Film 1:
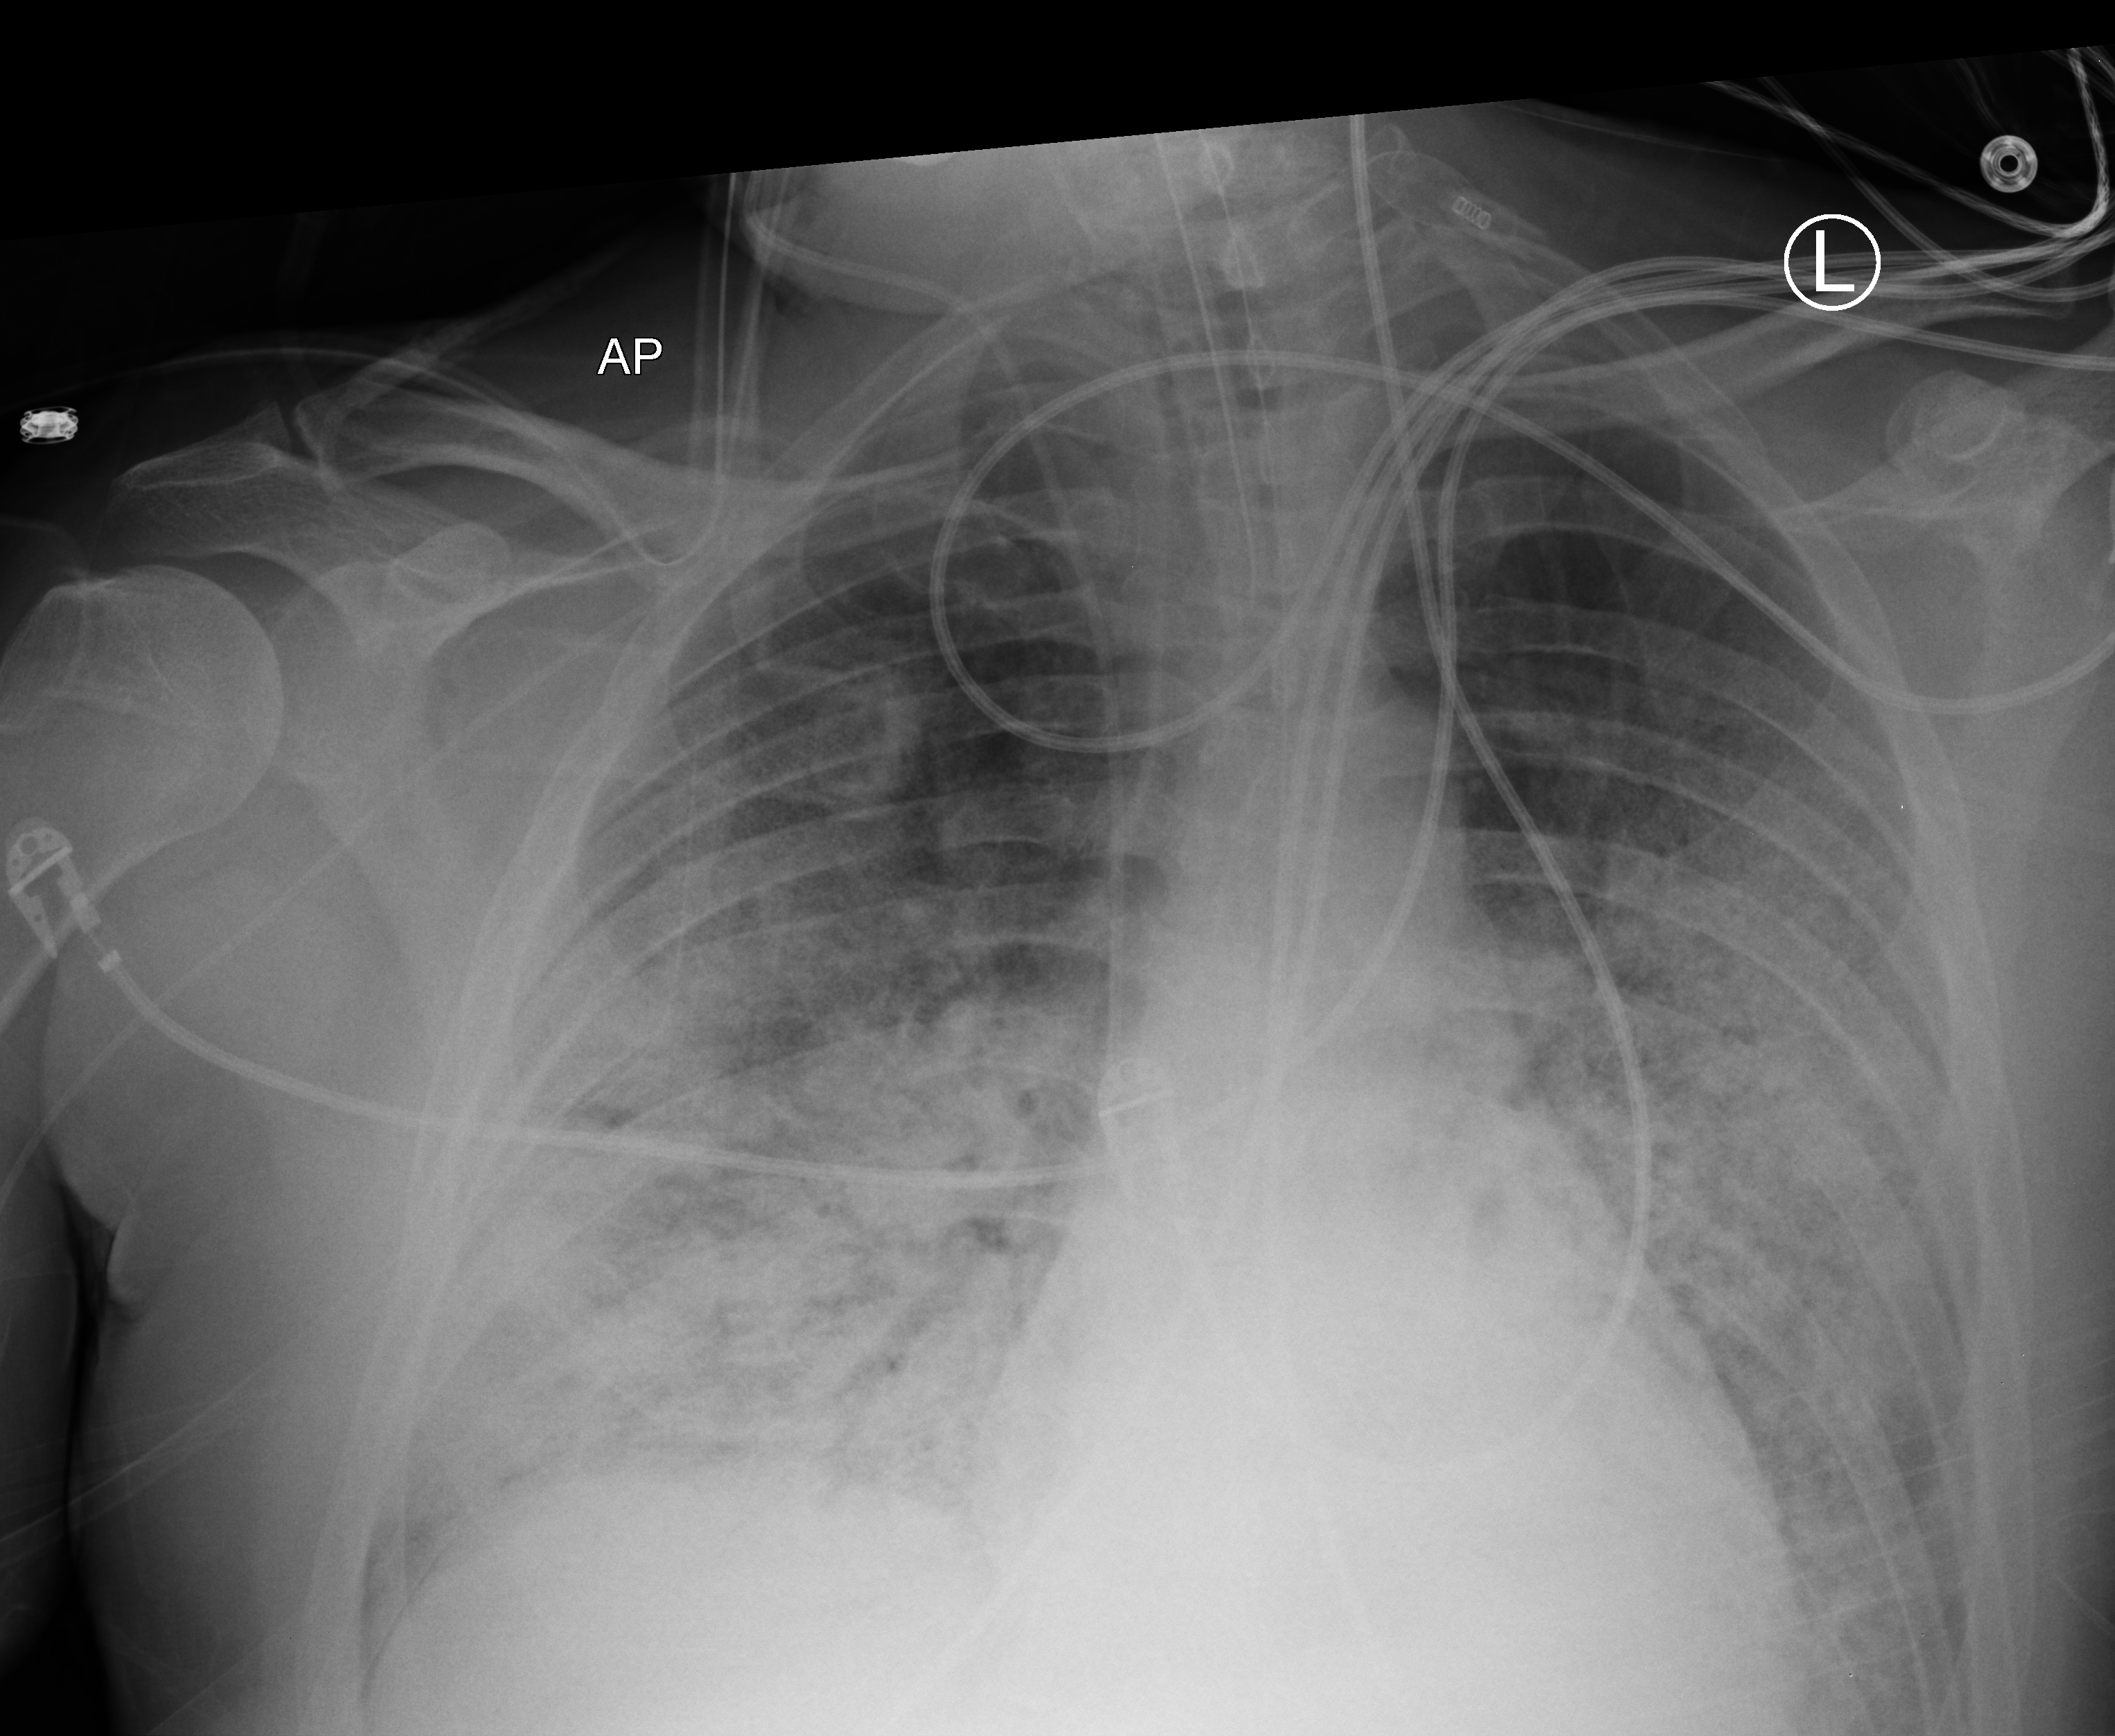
Chest X-ray, frontal view.
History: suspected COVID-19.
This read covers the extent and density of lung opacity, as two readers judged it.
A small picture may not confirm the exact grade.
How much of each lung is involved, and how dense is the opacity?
Right lung: mixed opacity, mostly consolidation, involving 51–100% (readers differ). Left lung: mixed opacity, mostly consolidation, involving 51–100% (readers differ).
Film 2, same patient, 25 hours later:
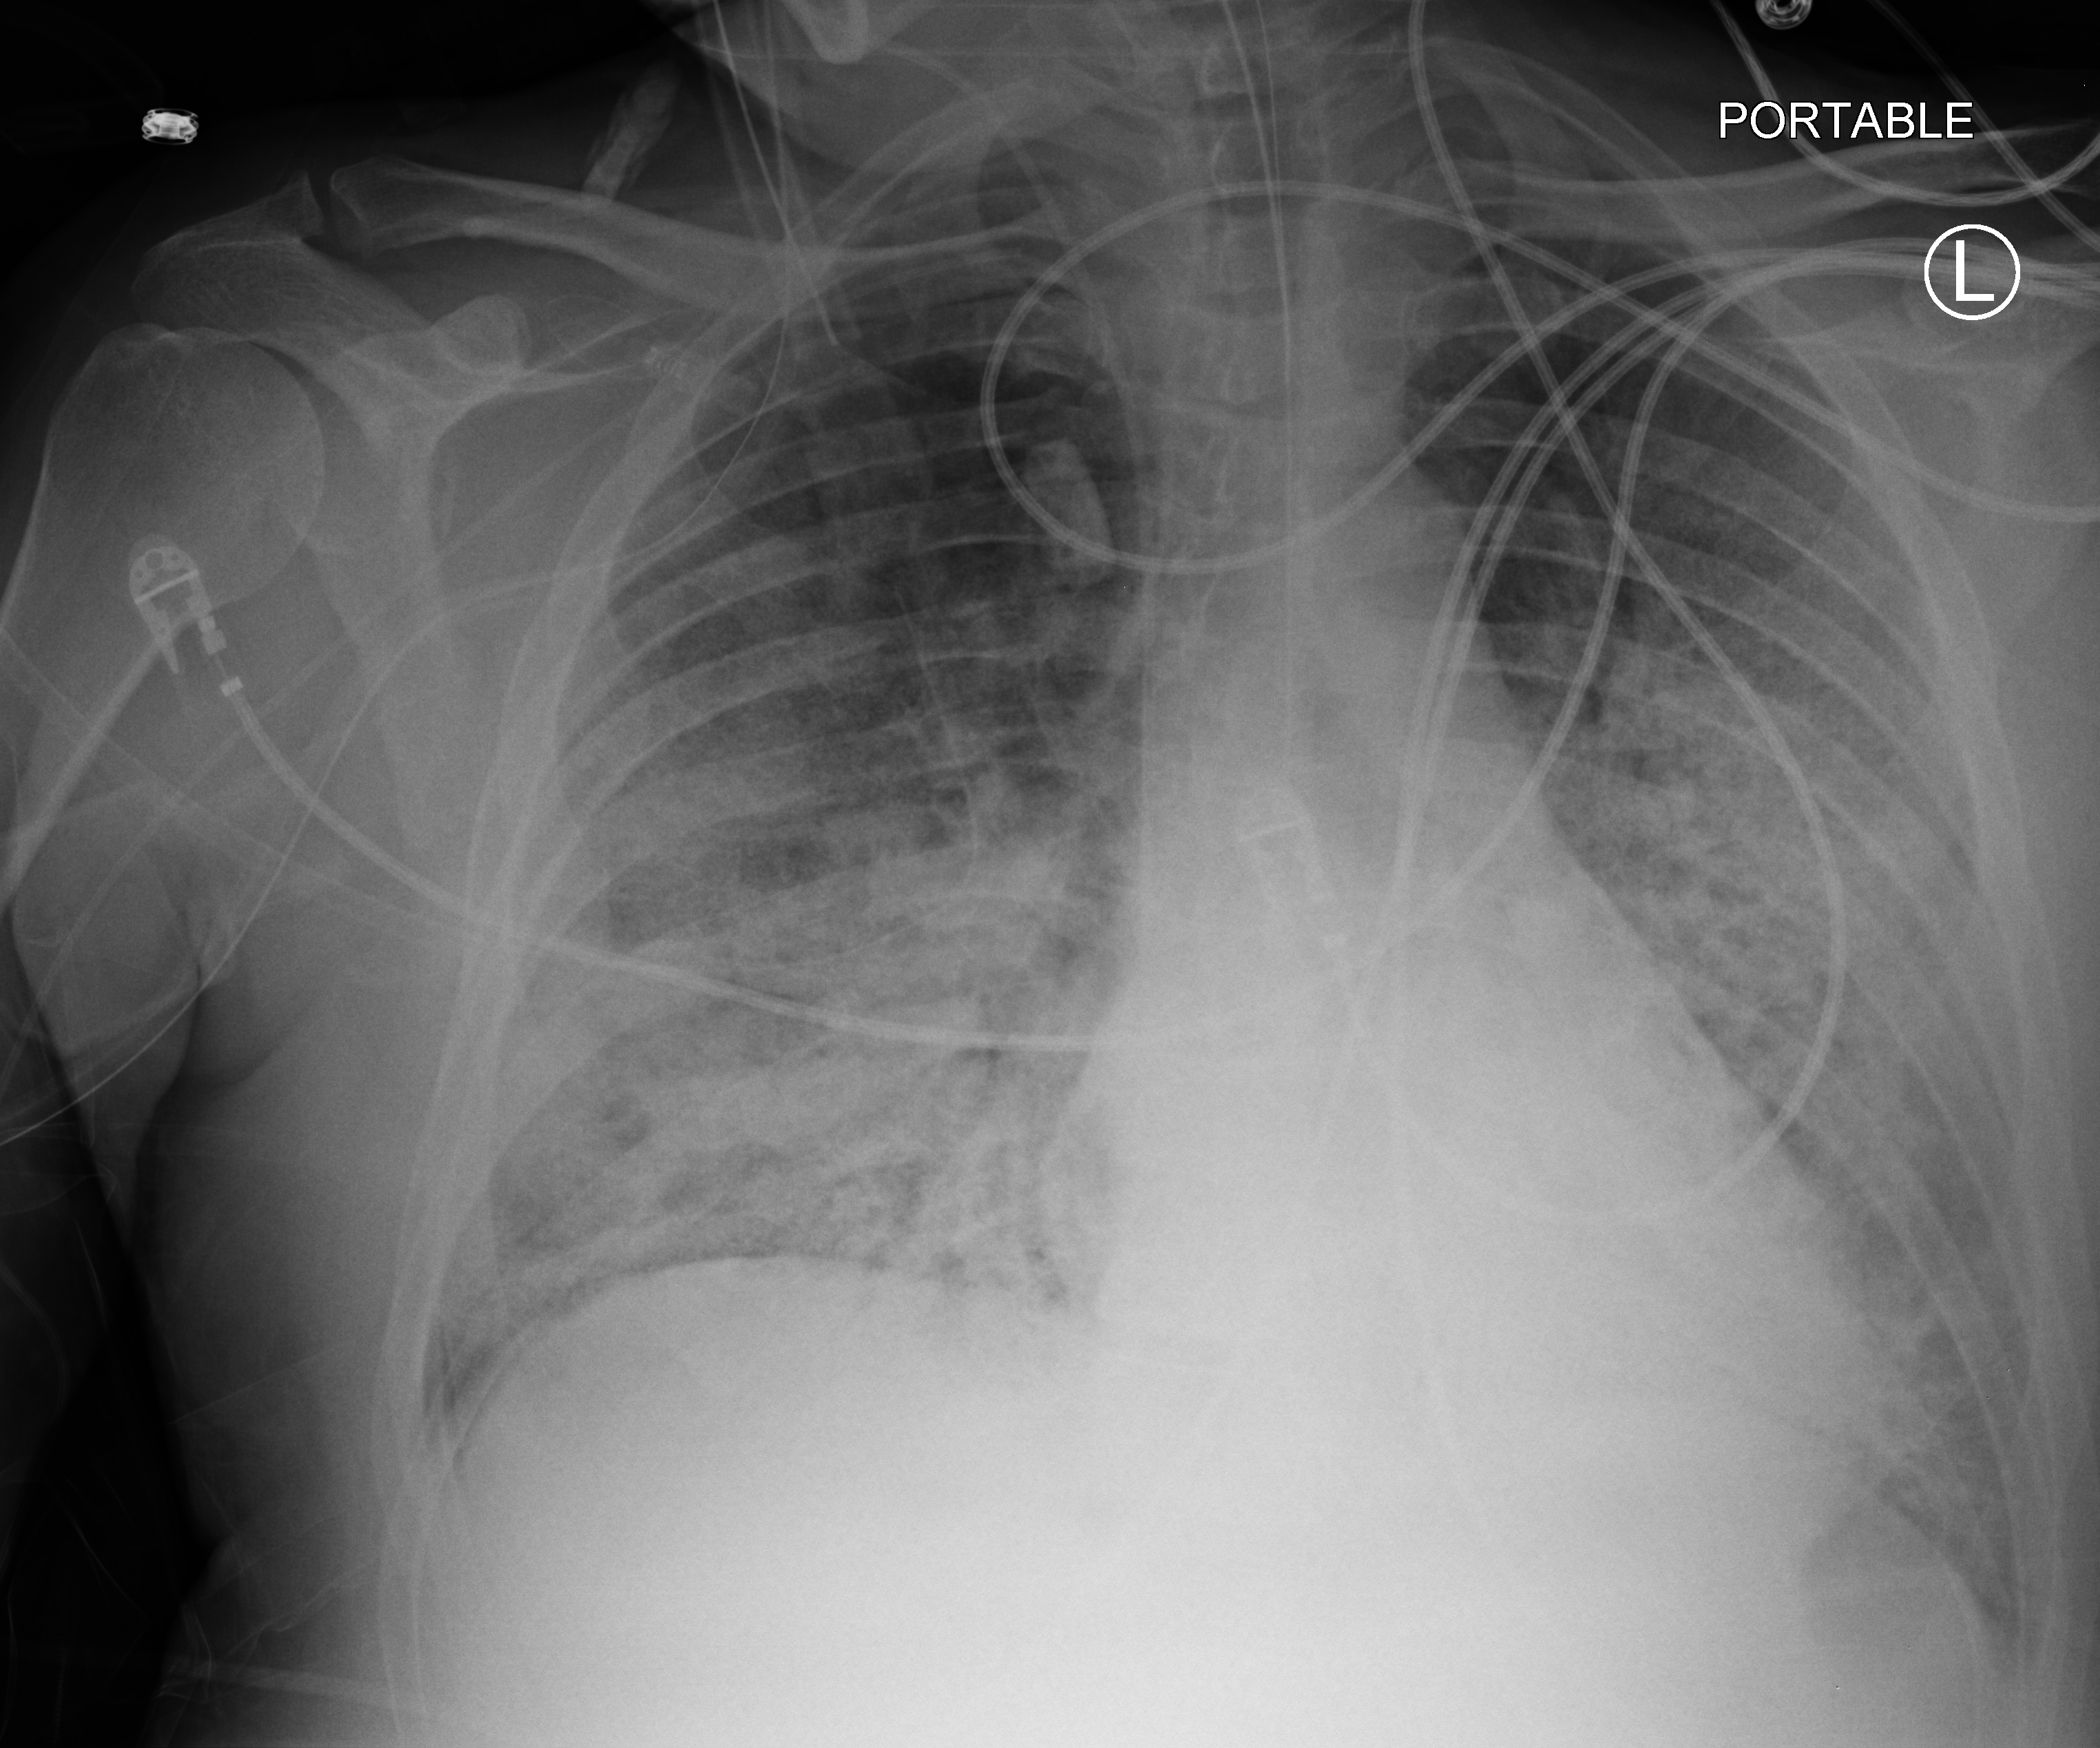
Right lung: mixed opacity, mostly consolidation, involving 51–75%. Left lung: mixed opacity, mostly consolidation, involving 51–100% (readers differ).
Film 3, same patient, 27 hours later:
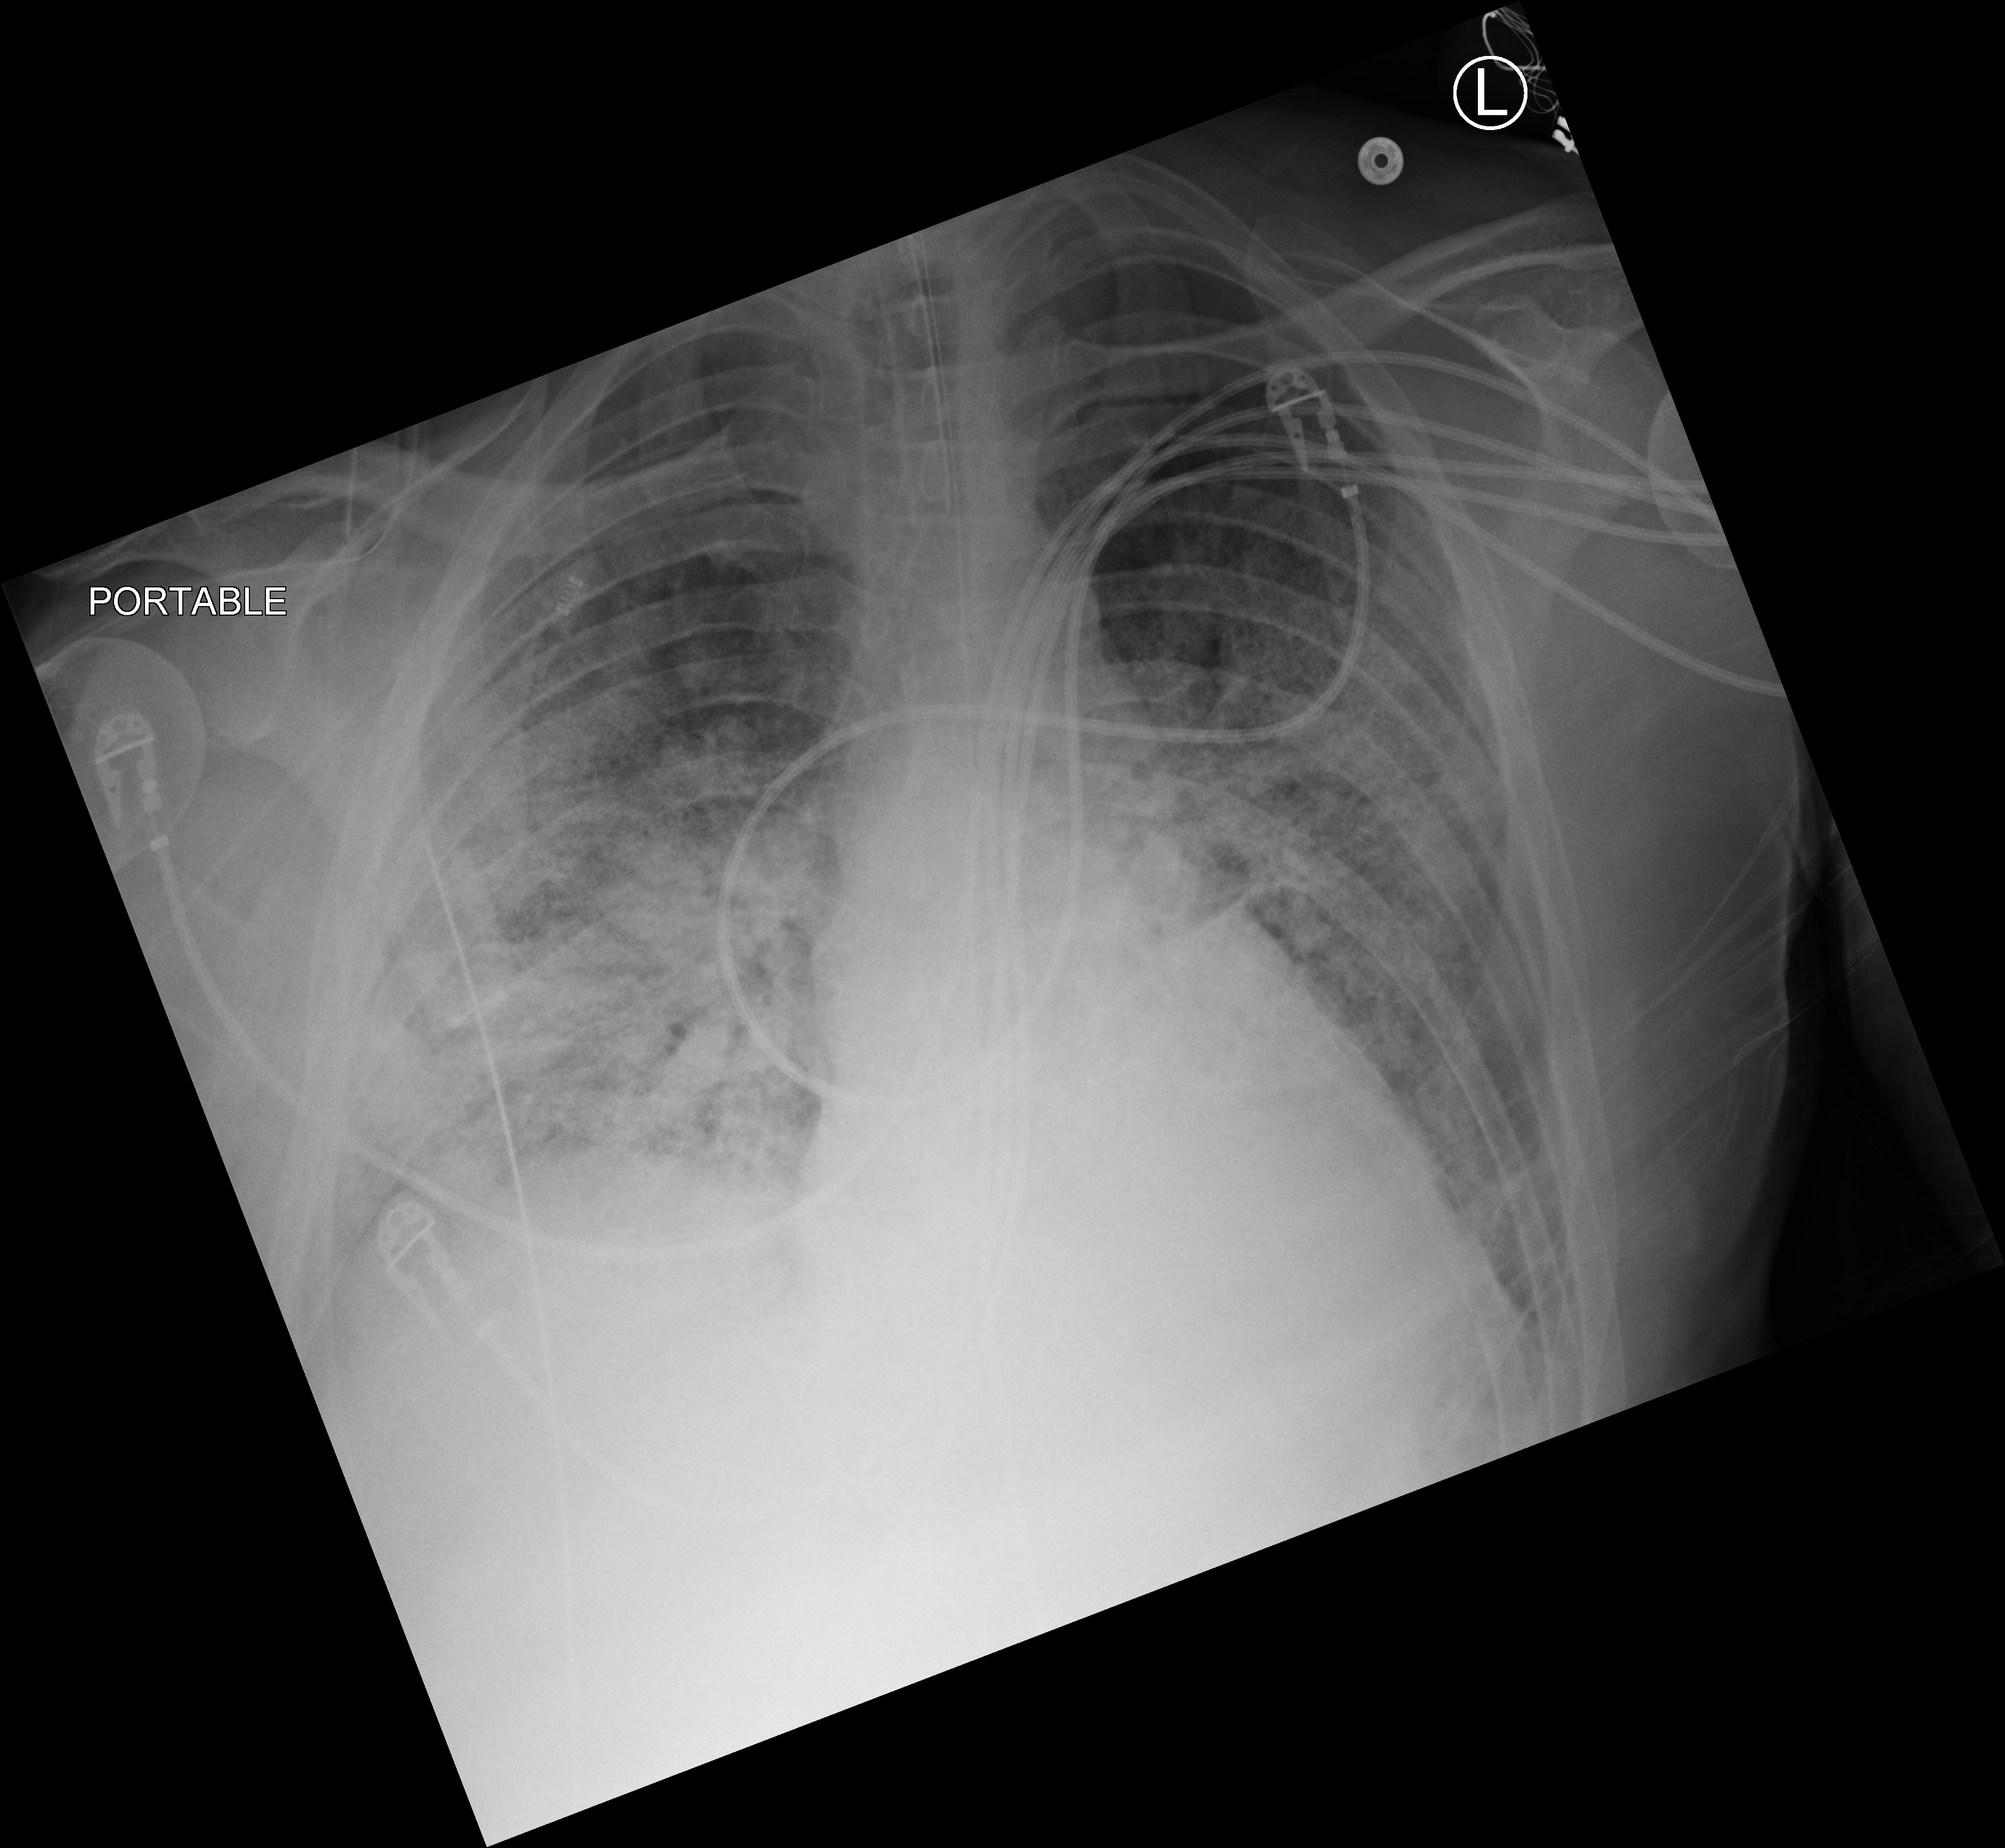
Right lung: mixed opacity, mostly consolidation, involving 51–100% (readers differ). Left lung: mixed opacity, mostly consolidation, involving 51–100% (readers differ).
Mean total extent is 7 of 8 on both the first and the last film.